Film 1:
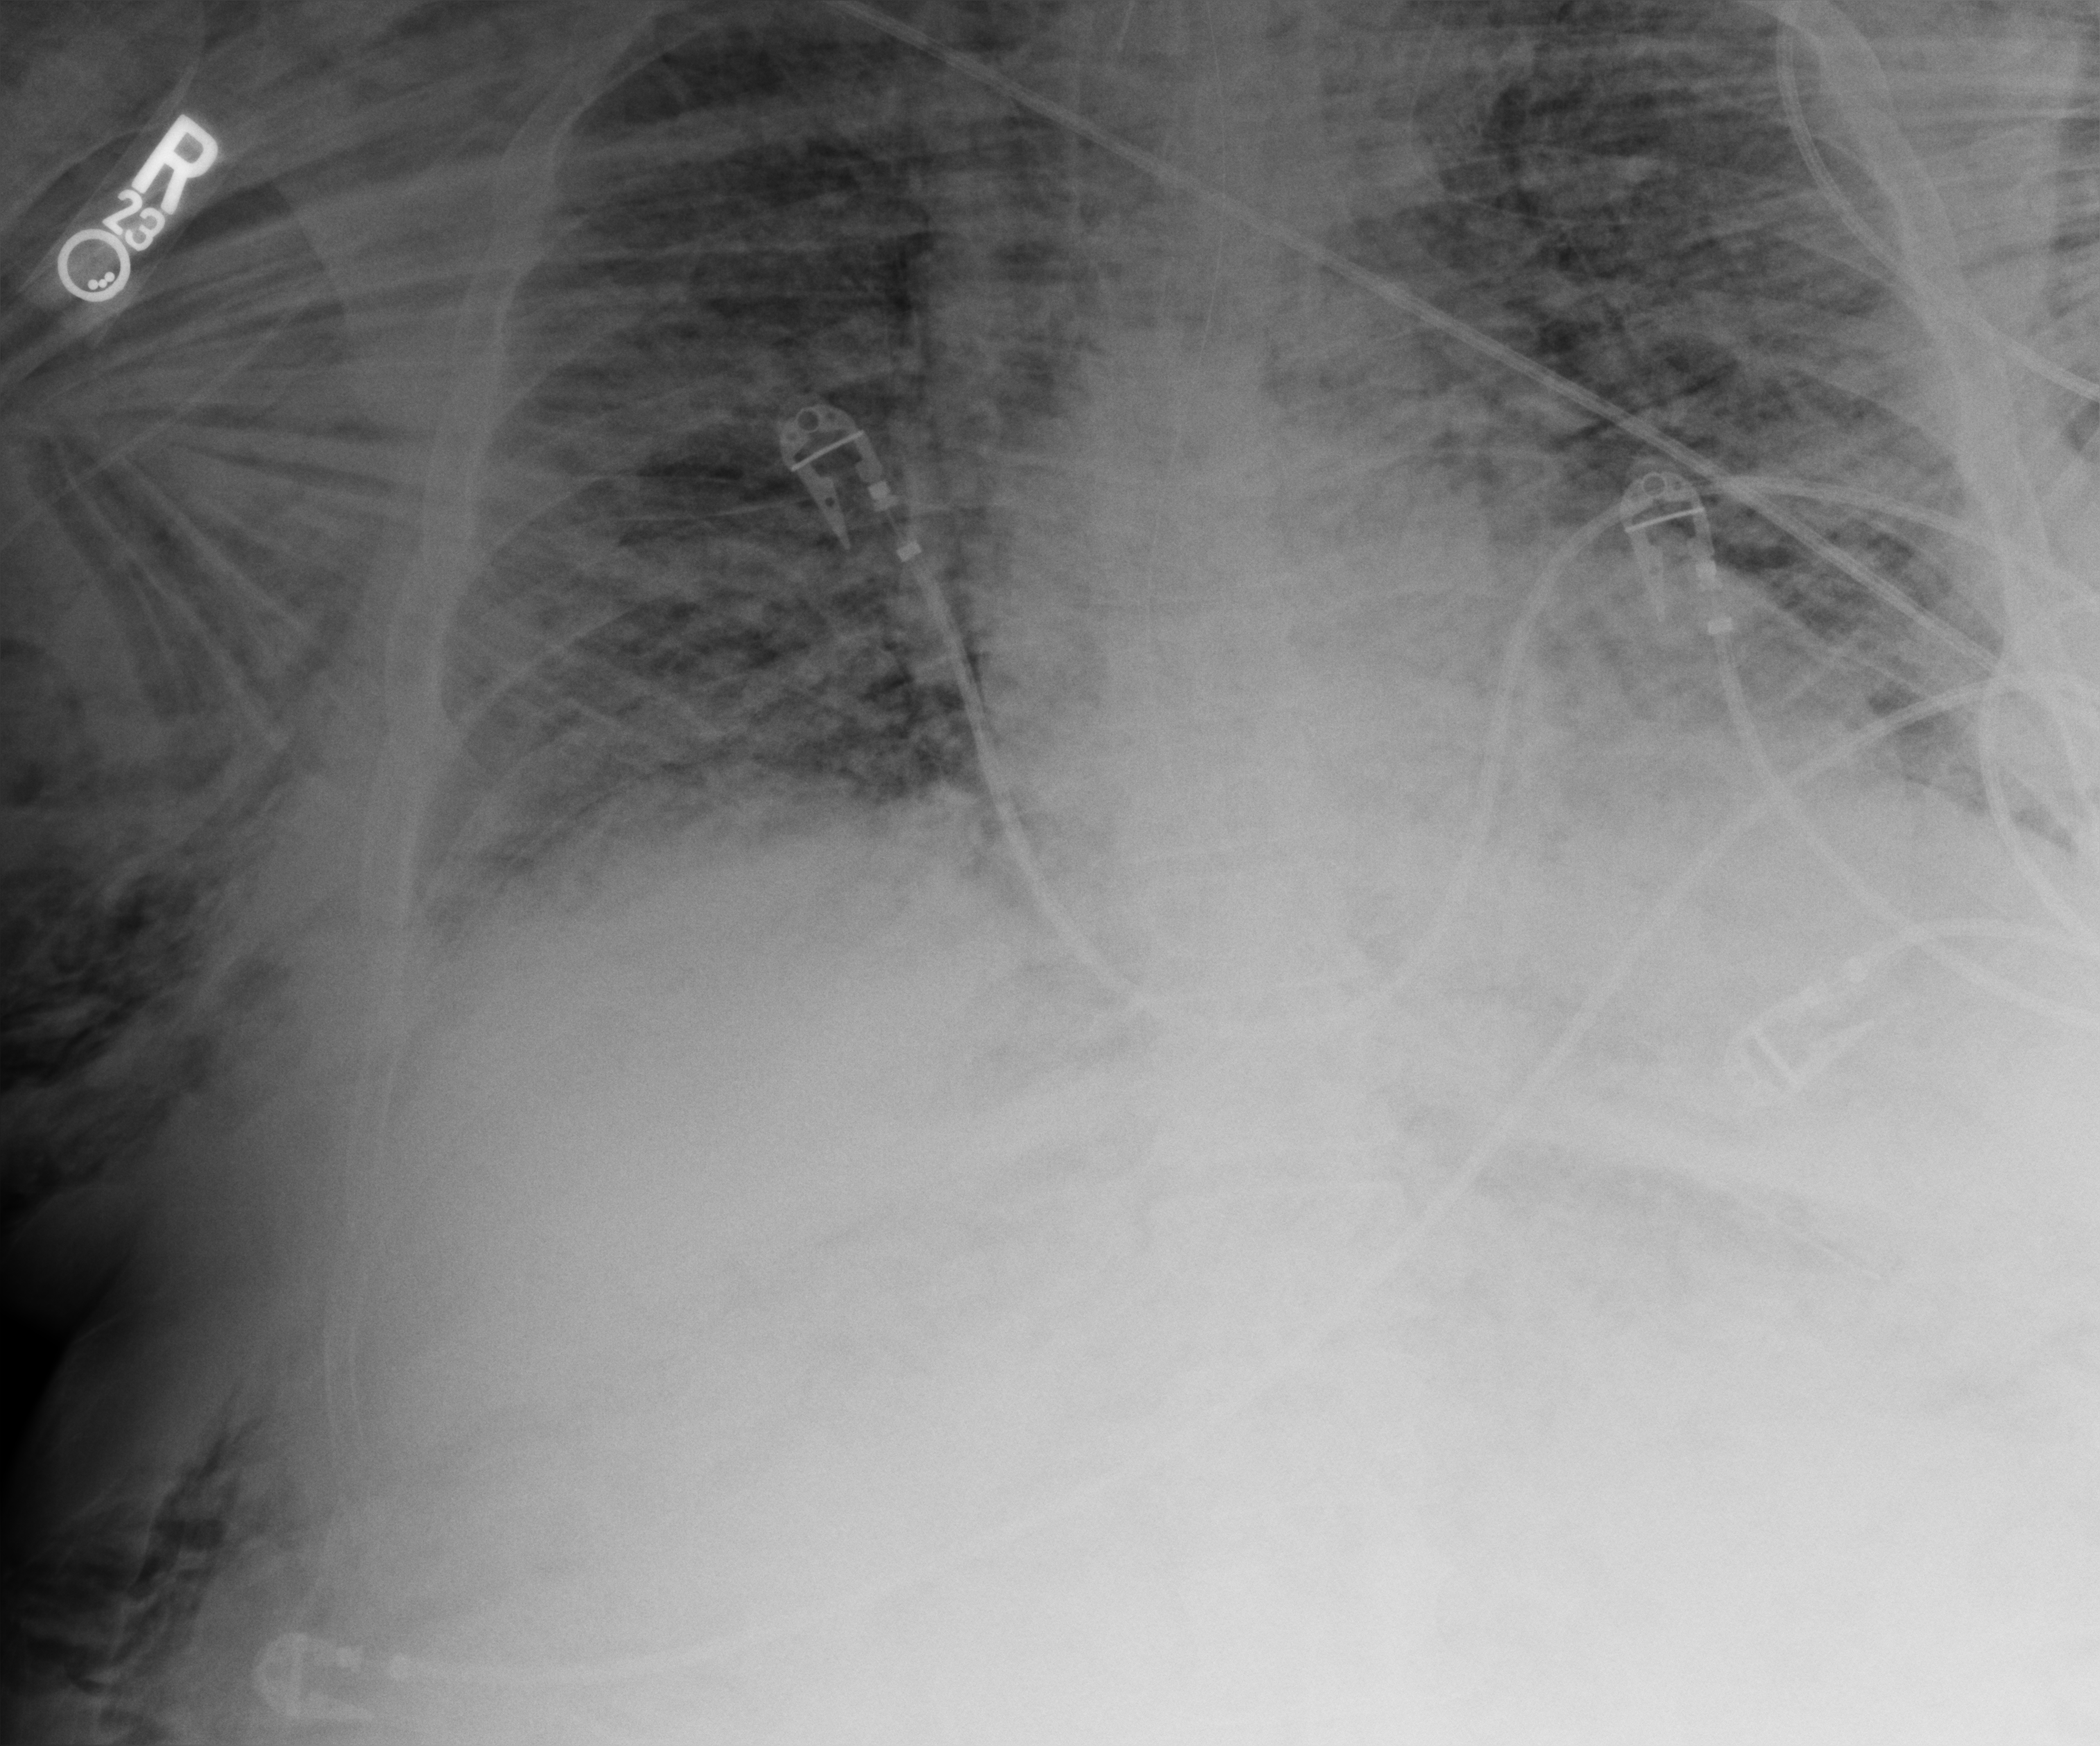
Frontal chest film.
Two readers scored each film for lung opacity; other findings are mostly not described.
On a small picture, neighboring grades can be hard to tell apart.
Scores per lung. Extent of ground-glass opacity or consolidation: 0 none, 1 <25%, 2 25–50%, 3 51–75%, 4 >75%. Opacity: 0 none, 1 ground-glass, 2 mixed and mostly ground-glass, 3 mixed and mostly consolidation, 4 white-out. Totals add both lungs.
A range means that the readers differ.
Right lung extent 4, opacity 4; left lung extent 4, opacity 4. Mean totals: extent 8 of 8, opacity 8 of 8.
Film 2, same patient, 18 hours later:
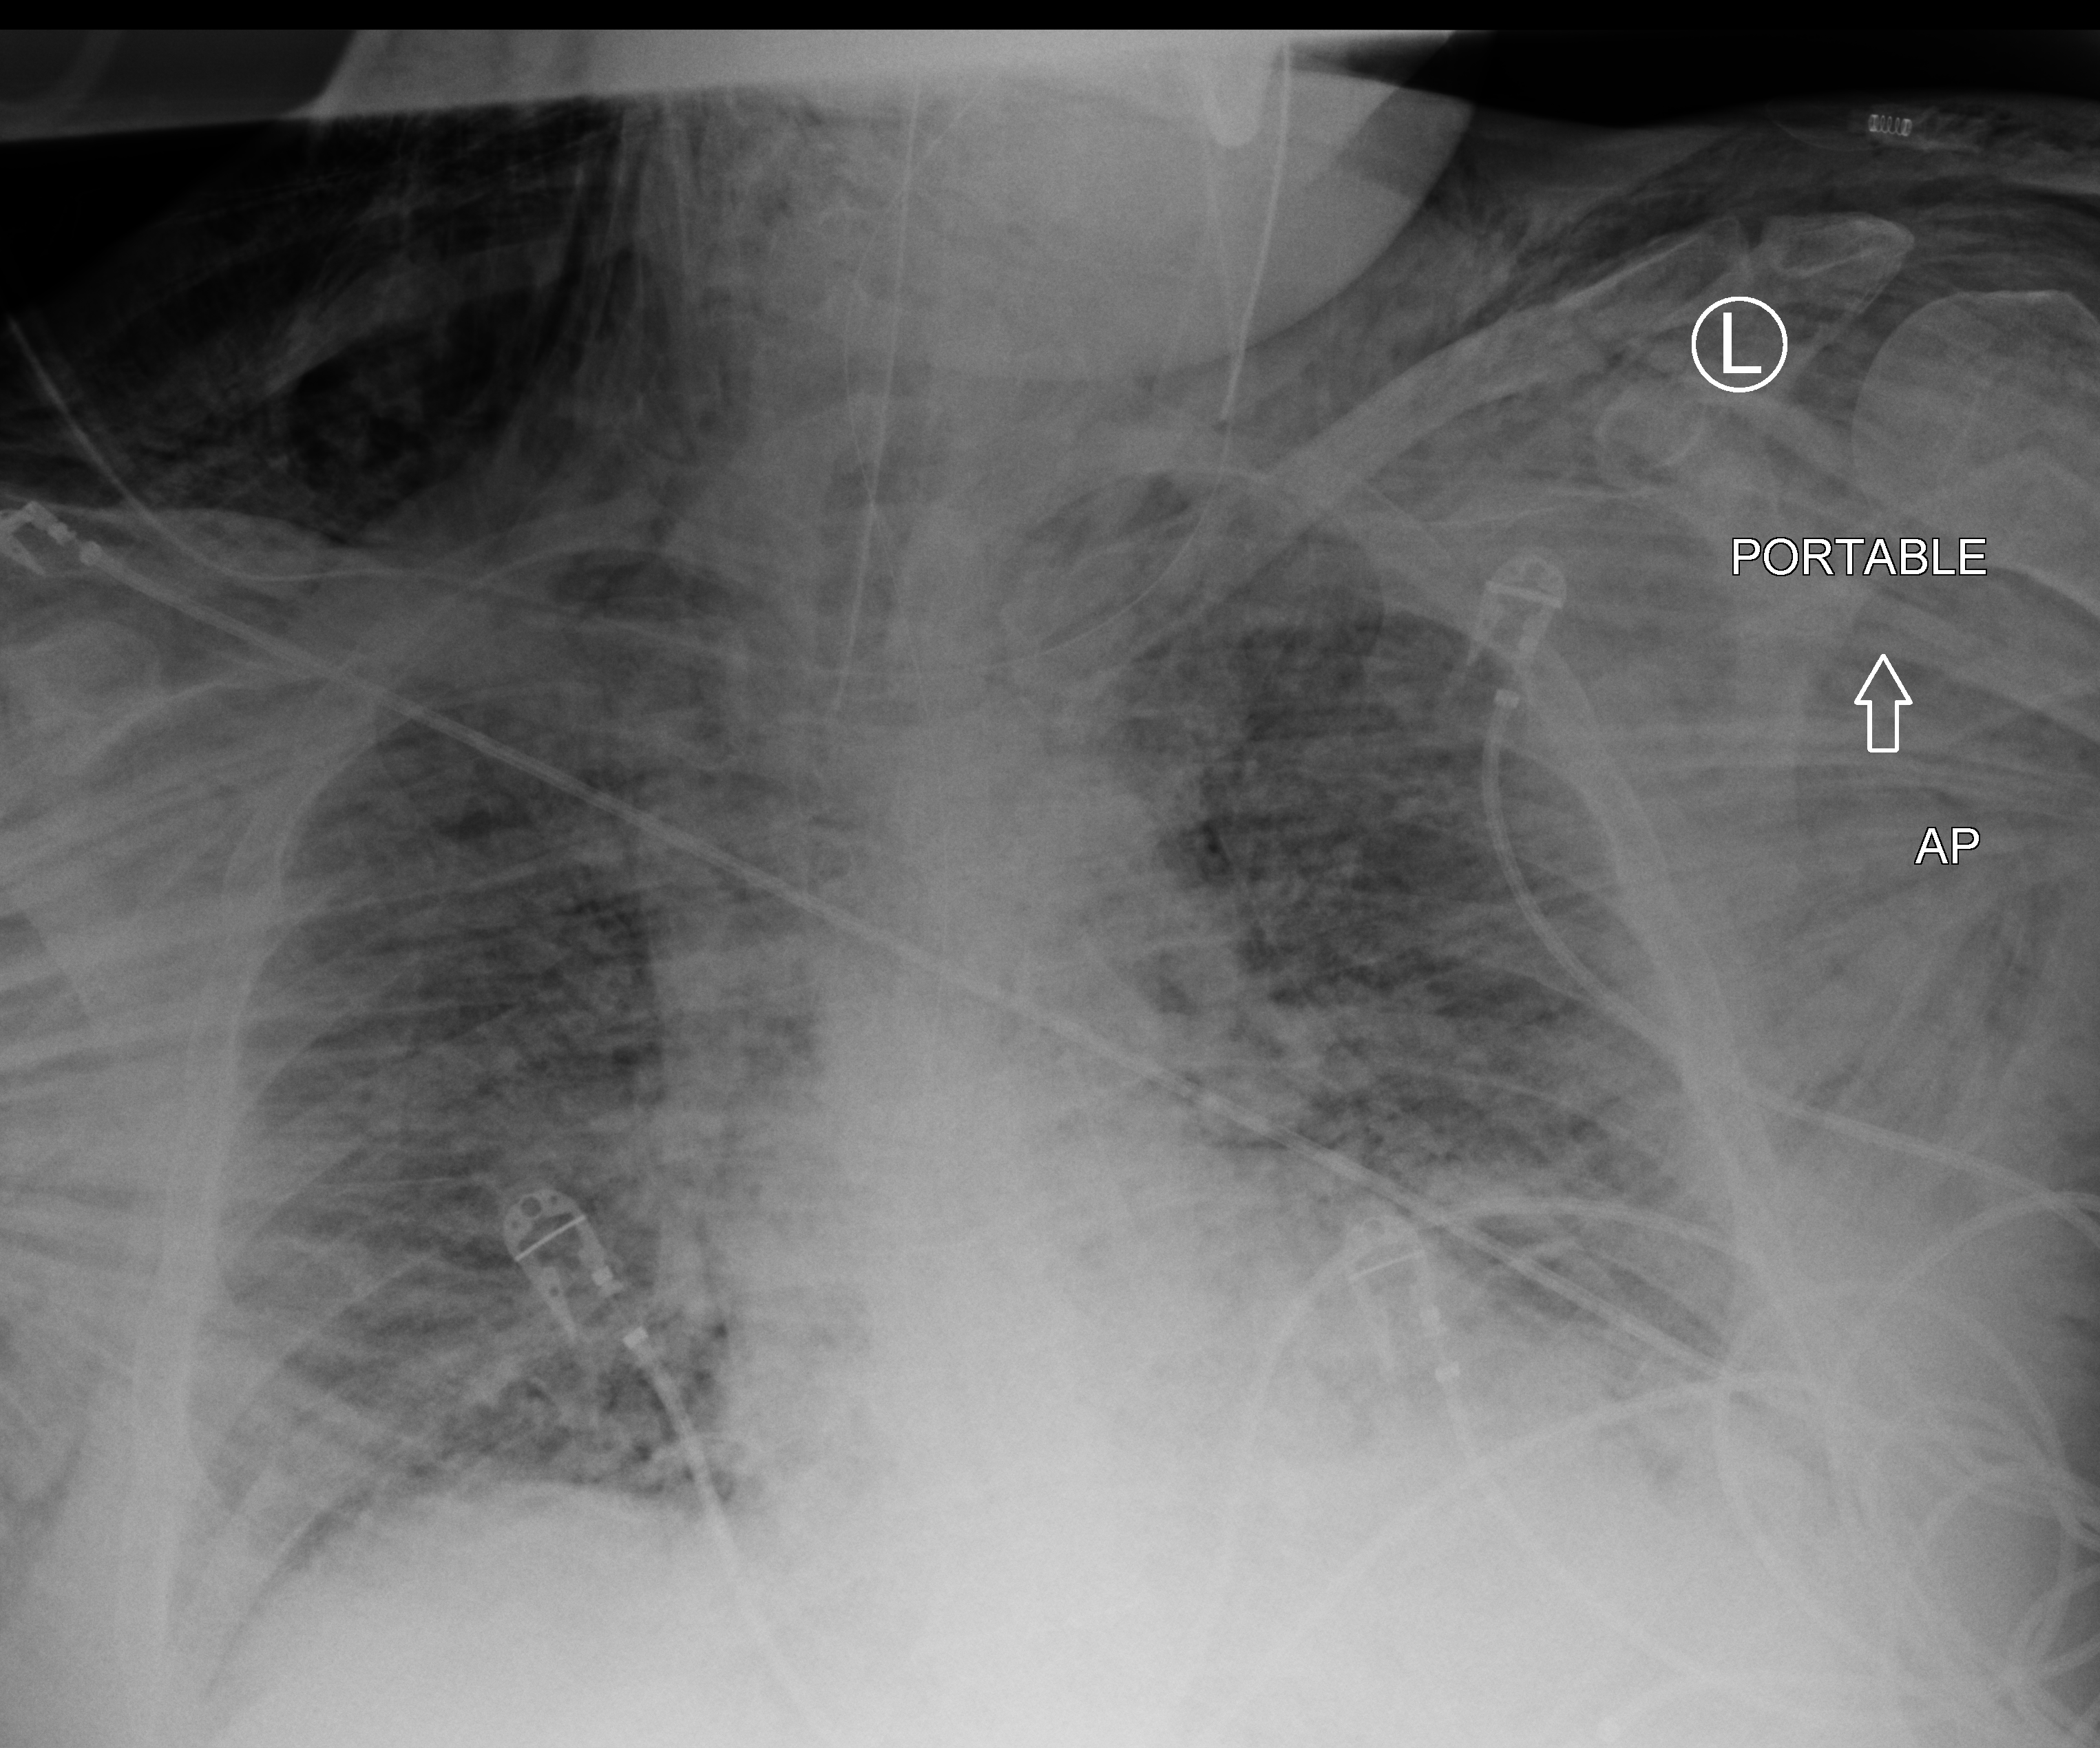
Right lung extent 4, opacity 2–3; left lung extent 4, opacity 2–3. Mean totals: extent 8 of 8, opacity 5 of 8.
The first and last films have the same mean total extent, 8 of 8.